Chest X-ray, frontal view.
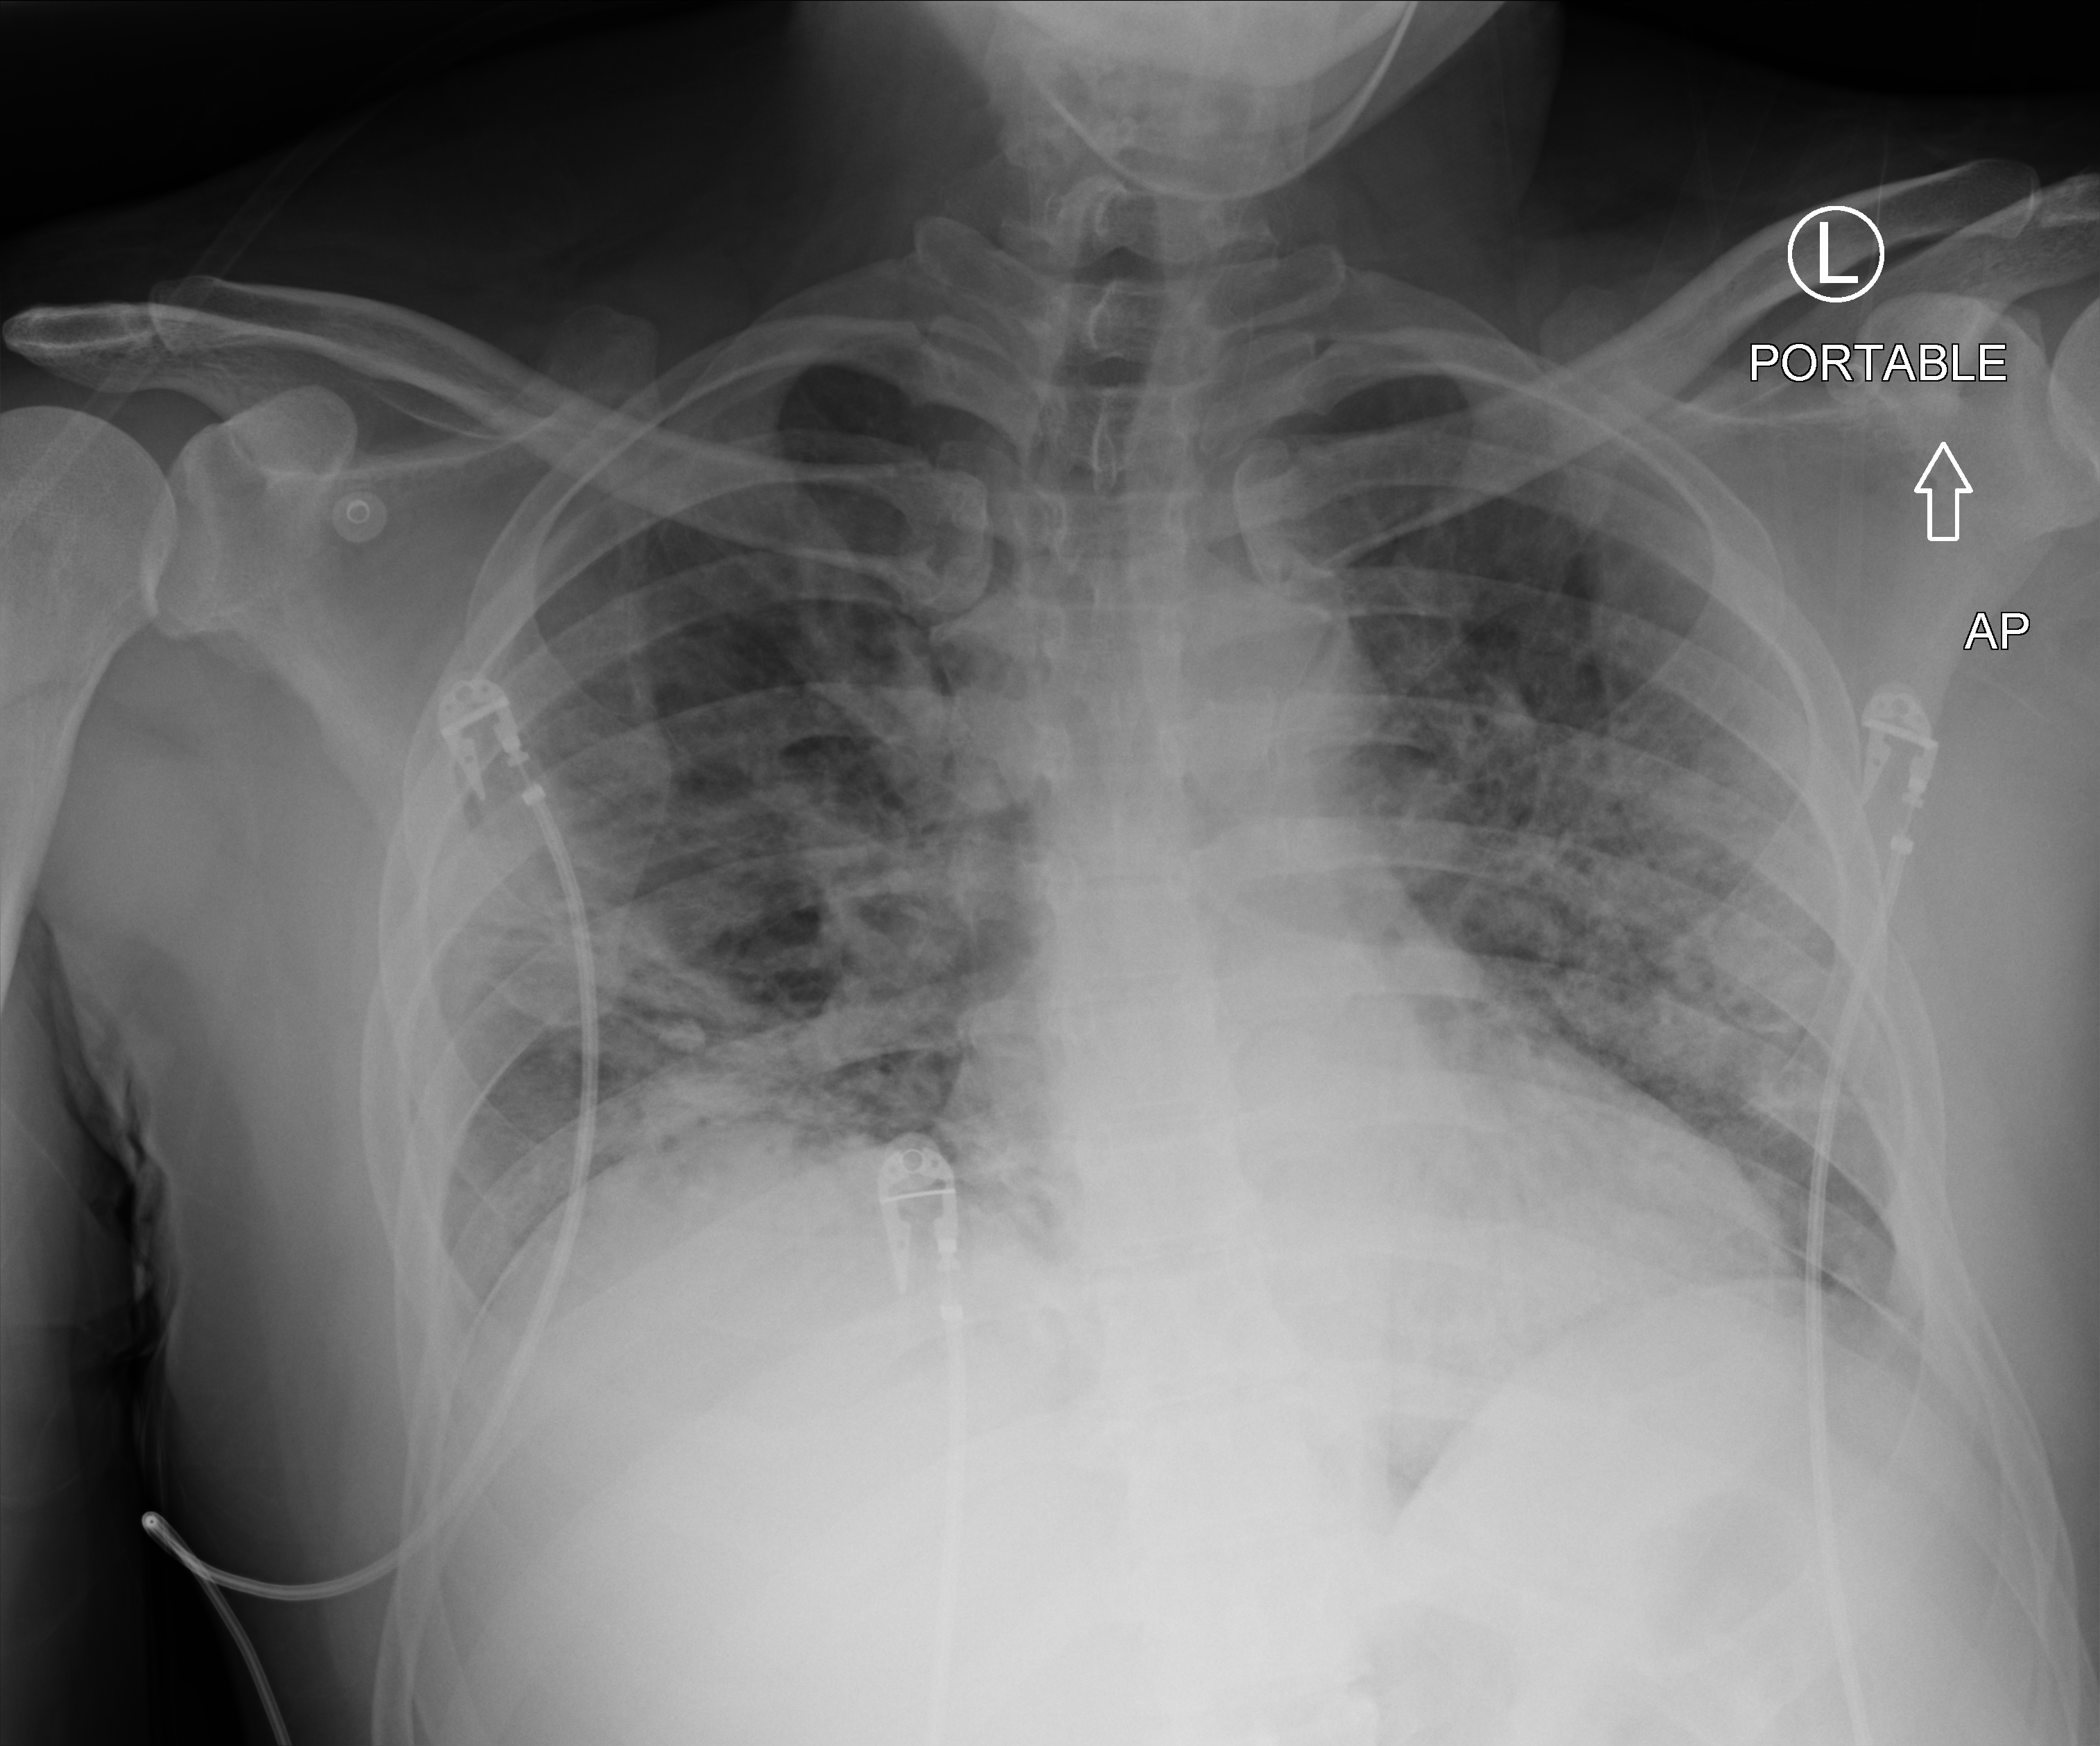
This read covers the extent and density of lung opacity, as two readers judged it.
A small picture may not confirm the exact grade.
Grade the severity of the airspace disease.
Right lung: mixed opacity, mostly ground-glass, involving 25–75% (readers differ). Left lung: mixed opacity, mostly ground-glass, involving 51–75%.